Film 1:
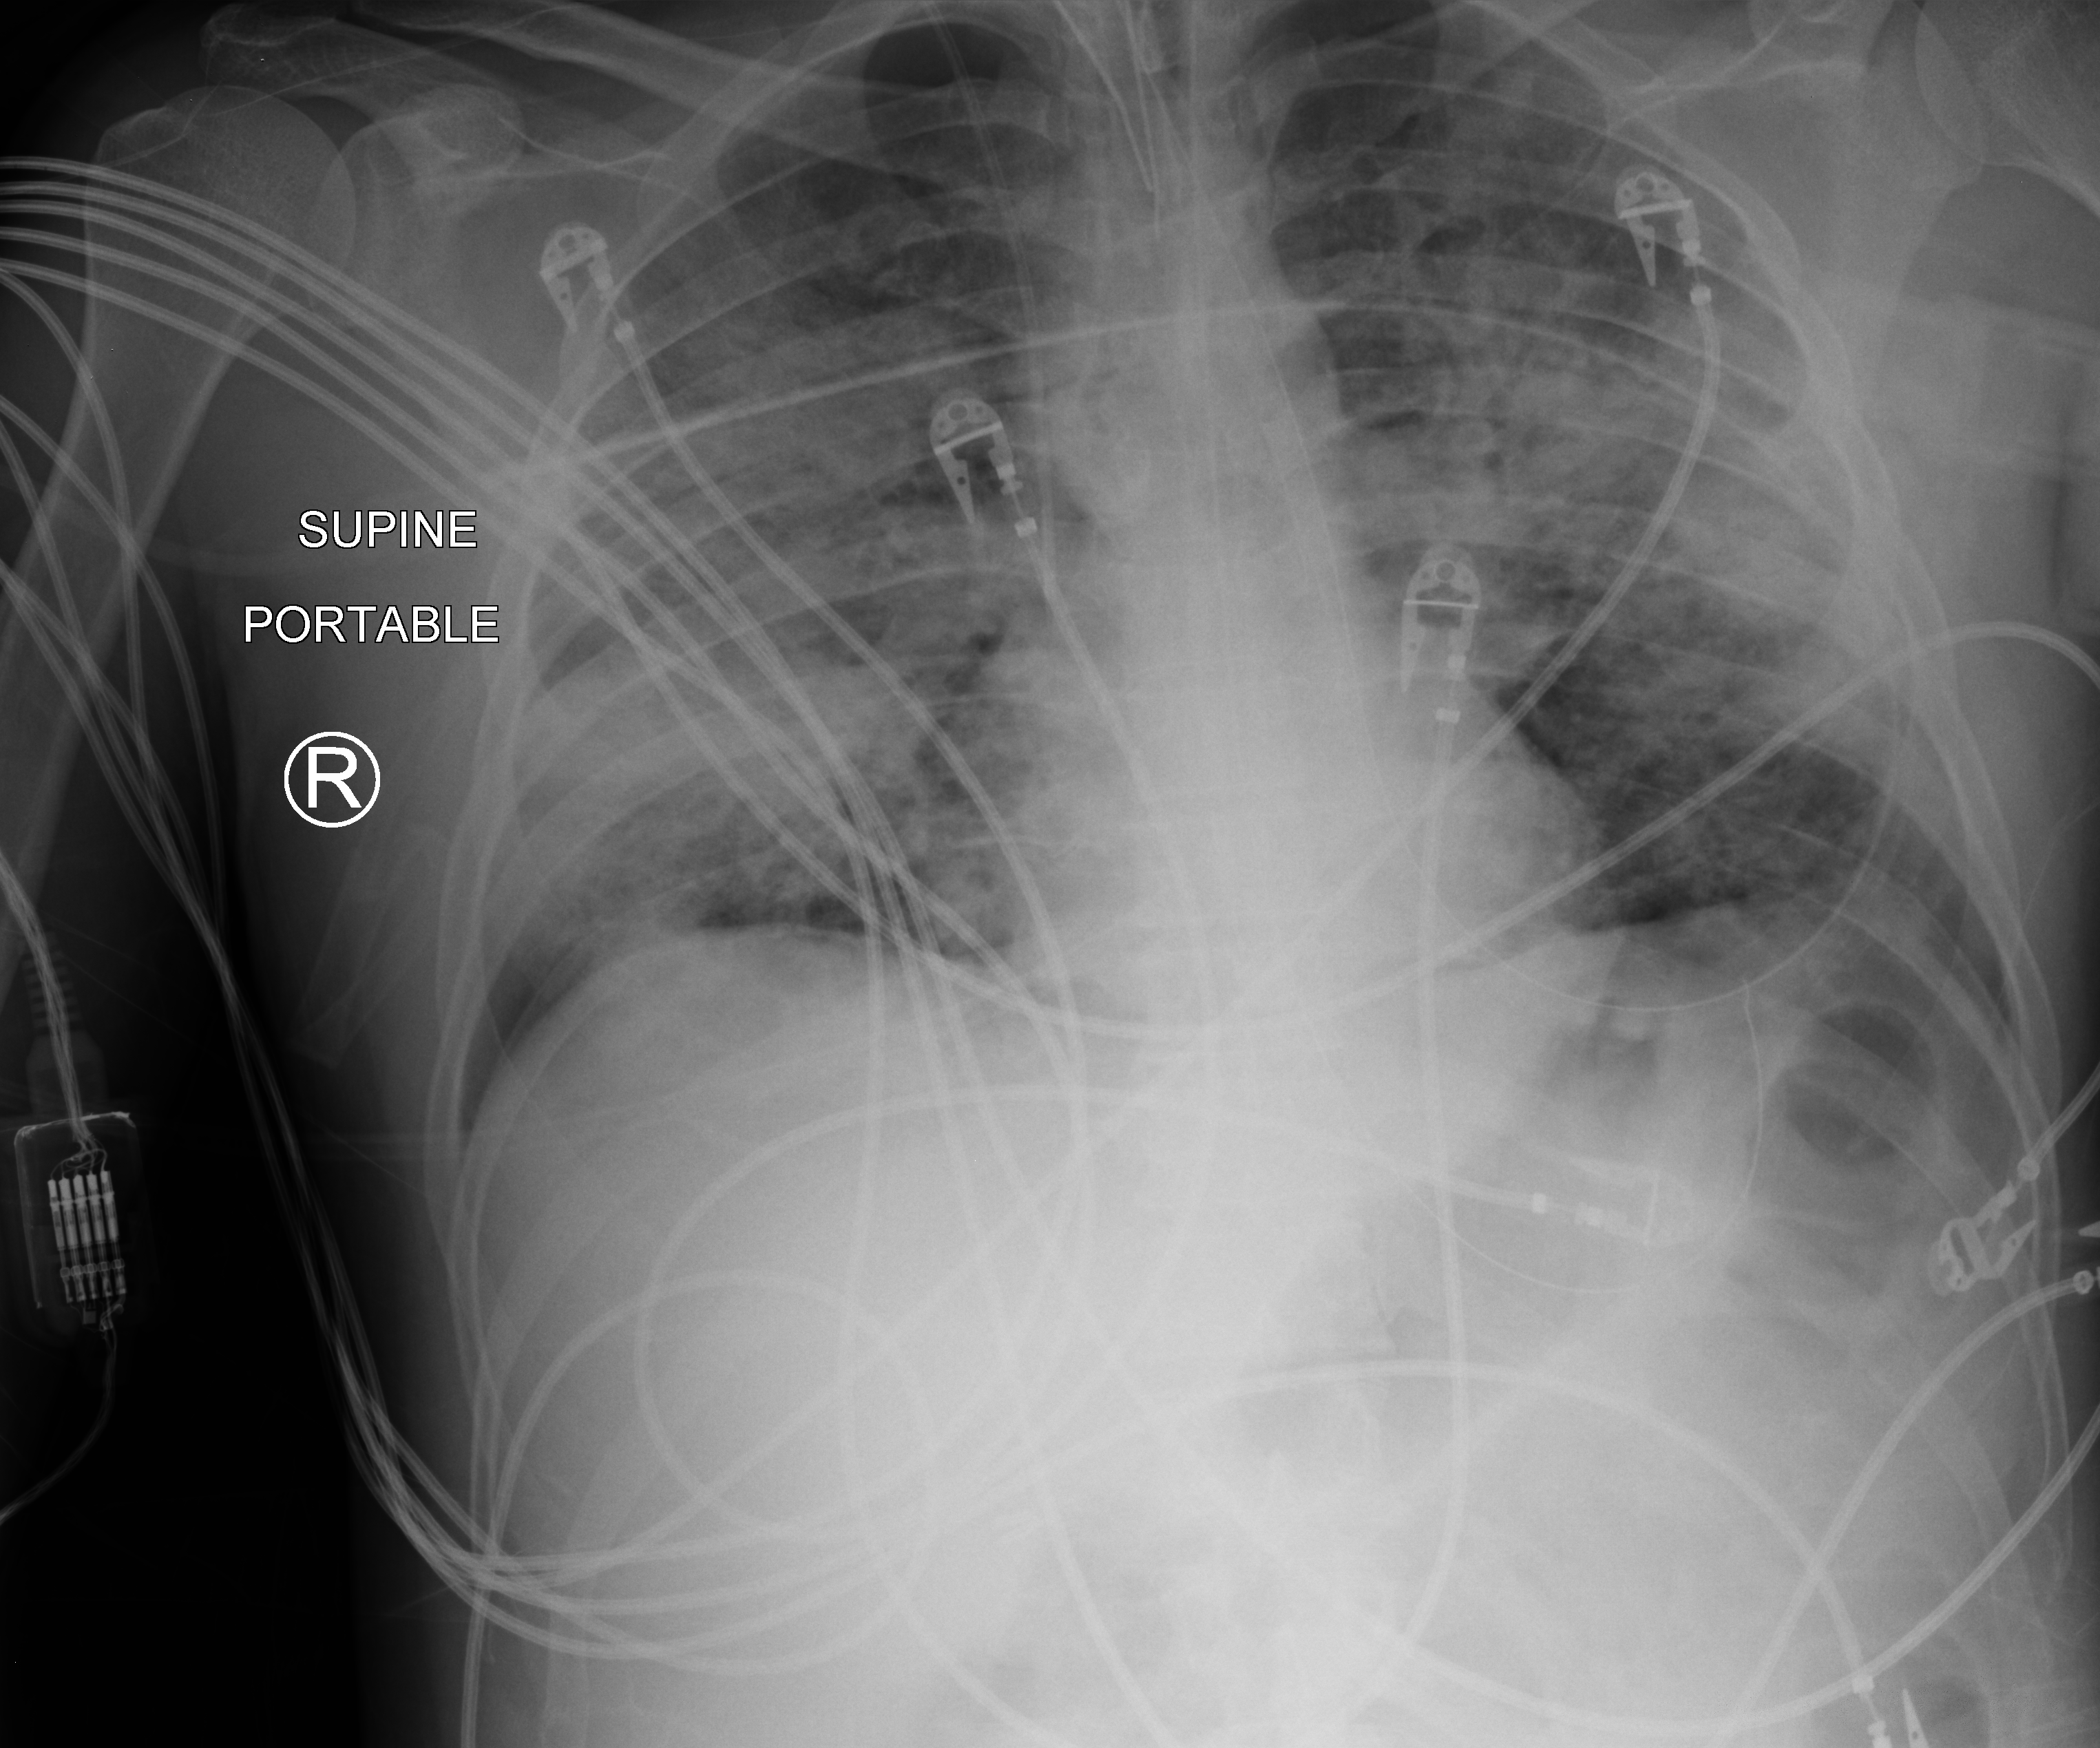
Frontal chest radiograph.
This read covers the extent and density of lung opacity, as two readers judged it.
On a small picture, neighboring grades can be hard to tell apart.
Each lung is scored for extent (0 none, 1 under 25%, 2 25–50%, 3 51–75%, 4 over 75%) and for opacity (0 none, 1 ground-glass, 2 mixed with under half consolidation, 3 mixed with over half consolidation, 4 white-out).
Reader 1: extent right 4, left 4 (total 8); opacity right 3, left 3 (total 6).
Reader 2: extent right 3, left 3 (total 6); opacity right 3, left 3 (total 6).
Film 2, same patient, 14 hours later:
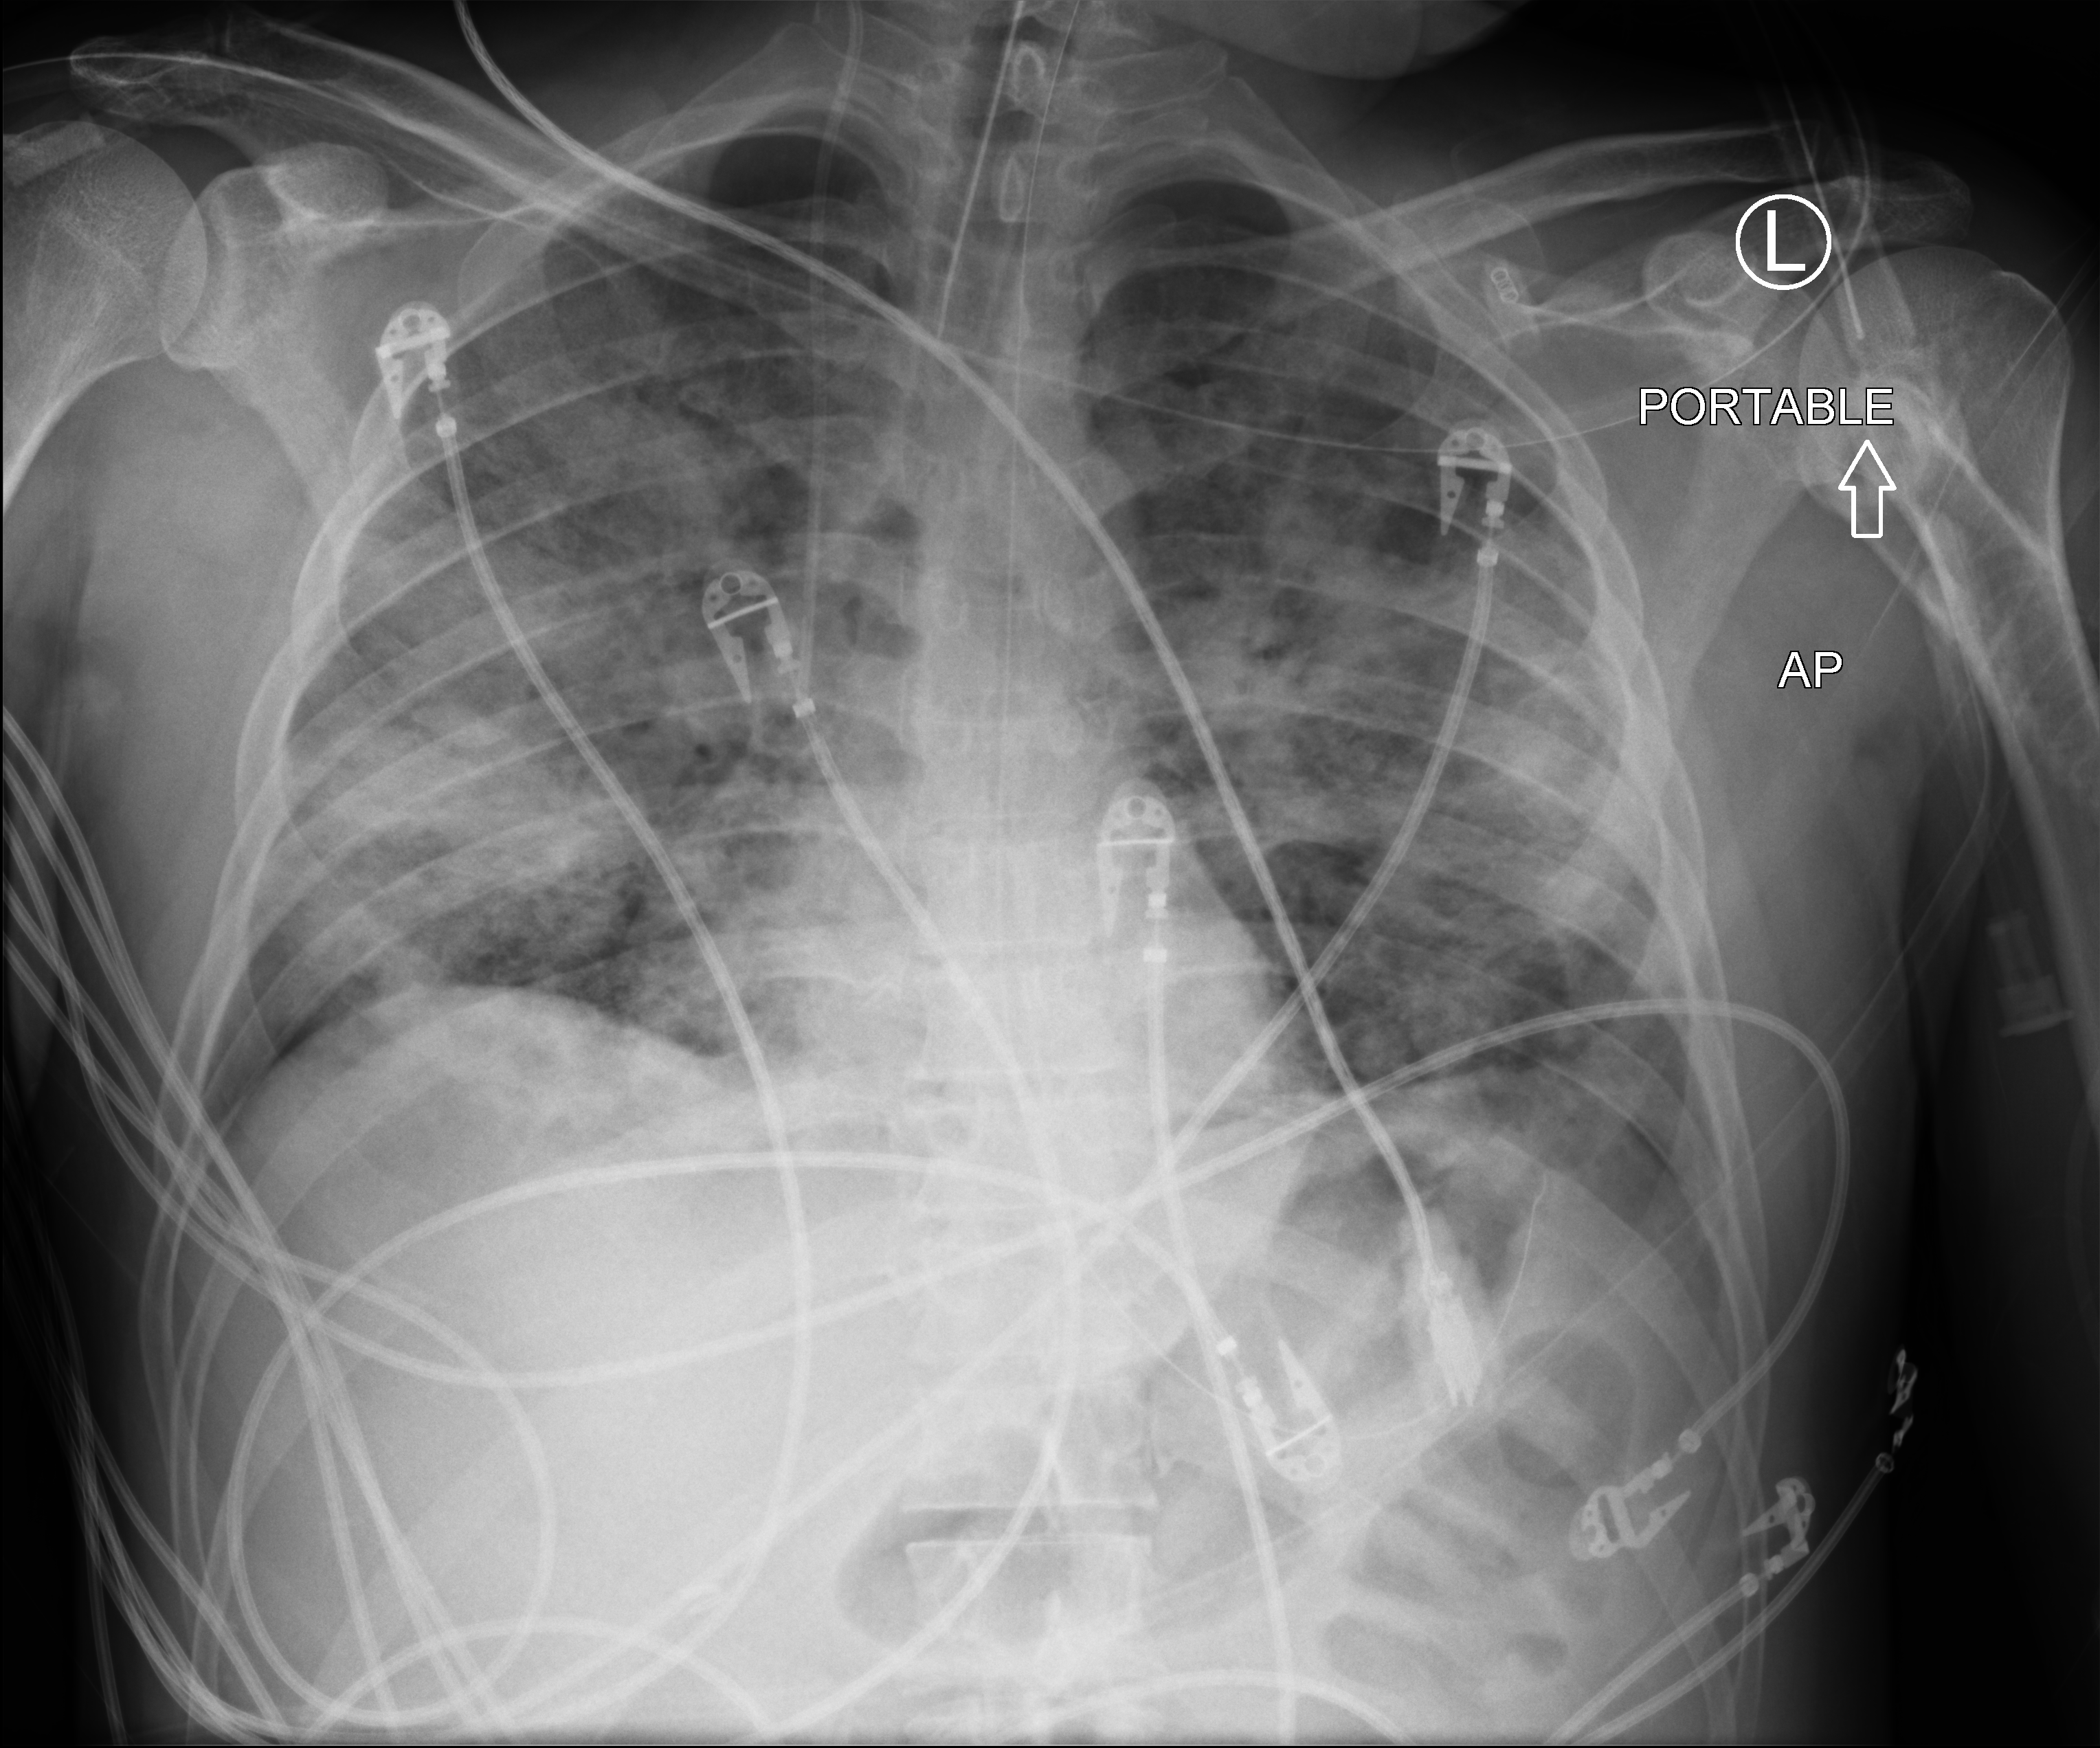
Reader 1: extent right 4, left 3 (total 7); opacity right 2, left 2 (total 4).
Reader 2: extent right 3, left 3 (total 6); opacity right 2, left 2 (total 4).
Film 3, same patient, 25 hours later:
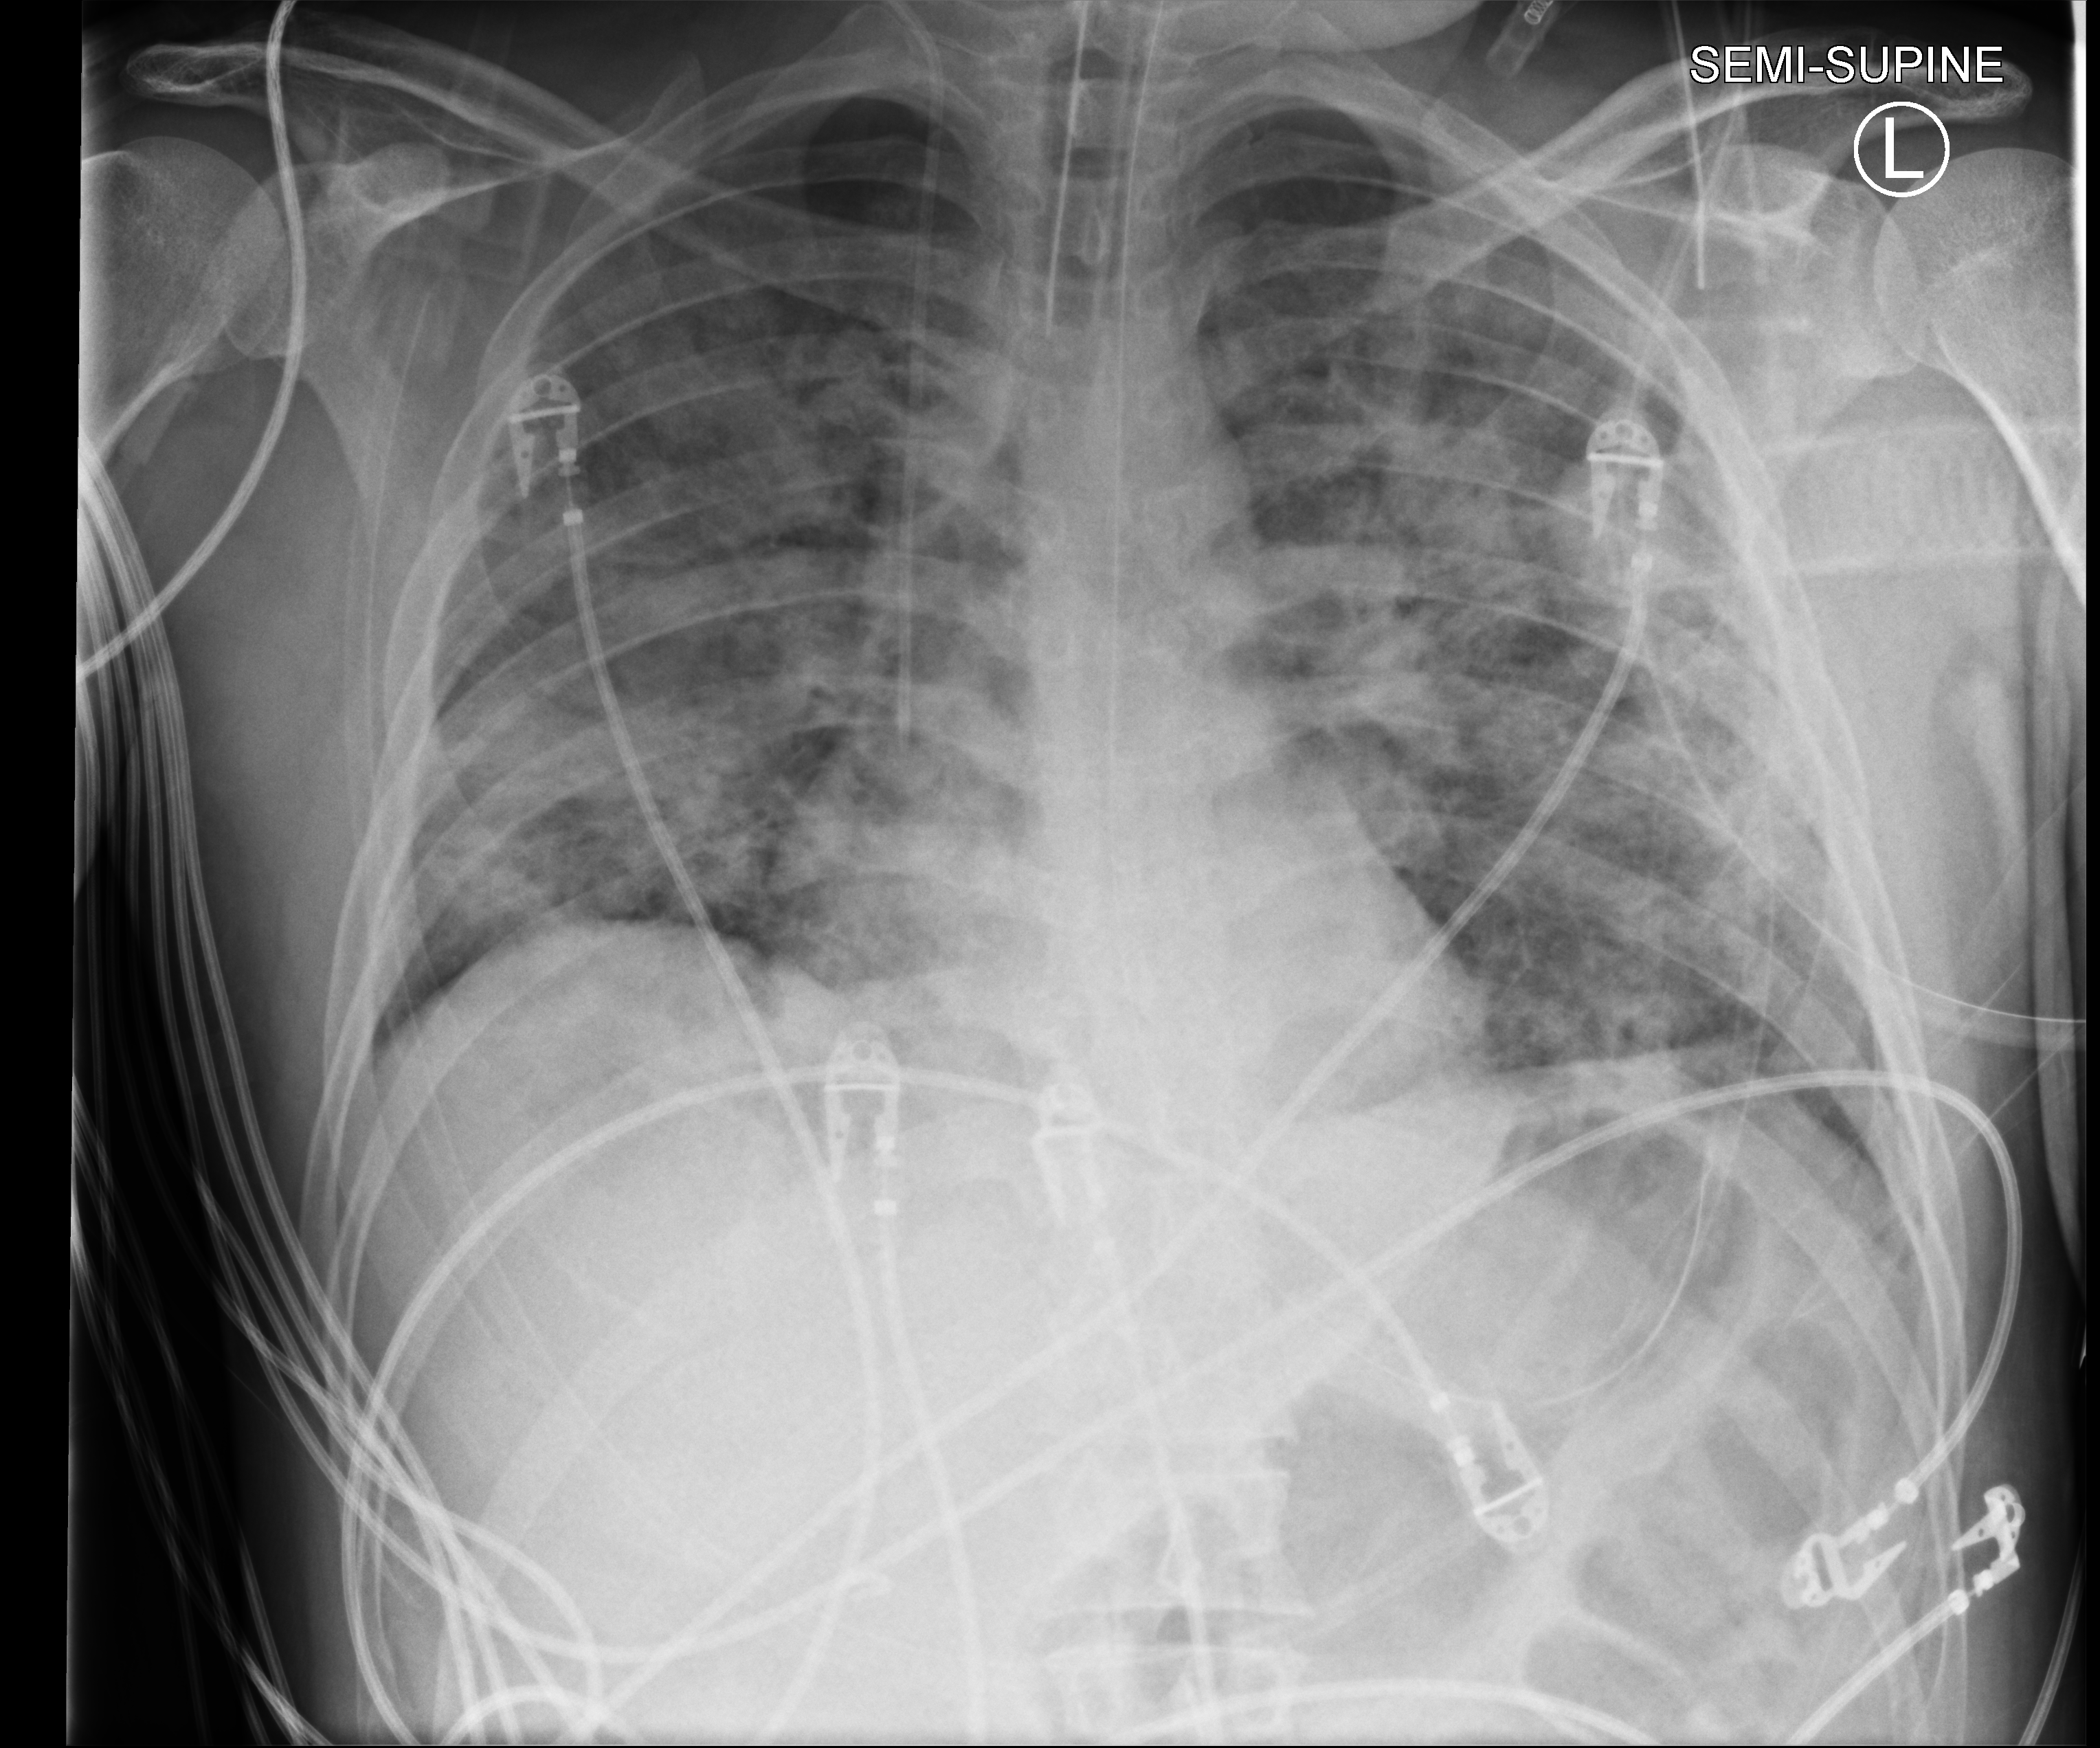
Reader 1: extent right 4, left 4 (total 8); opacity right 2, left 2 (total 4).
Reader 2: extent right 4, left 4 (total 8); opacity right 2, left 2 (total 4).
From the first film to the last, mean total extent rose from 7 to 8 of 8.